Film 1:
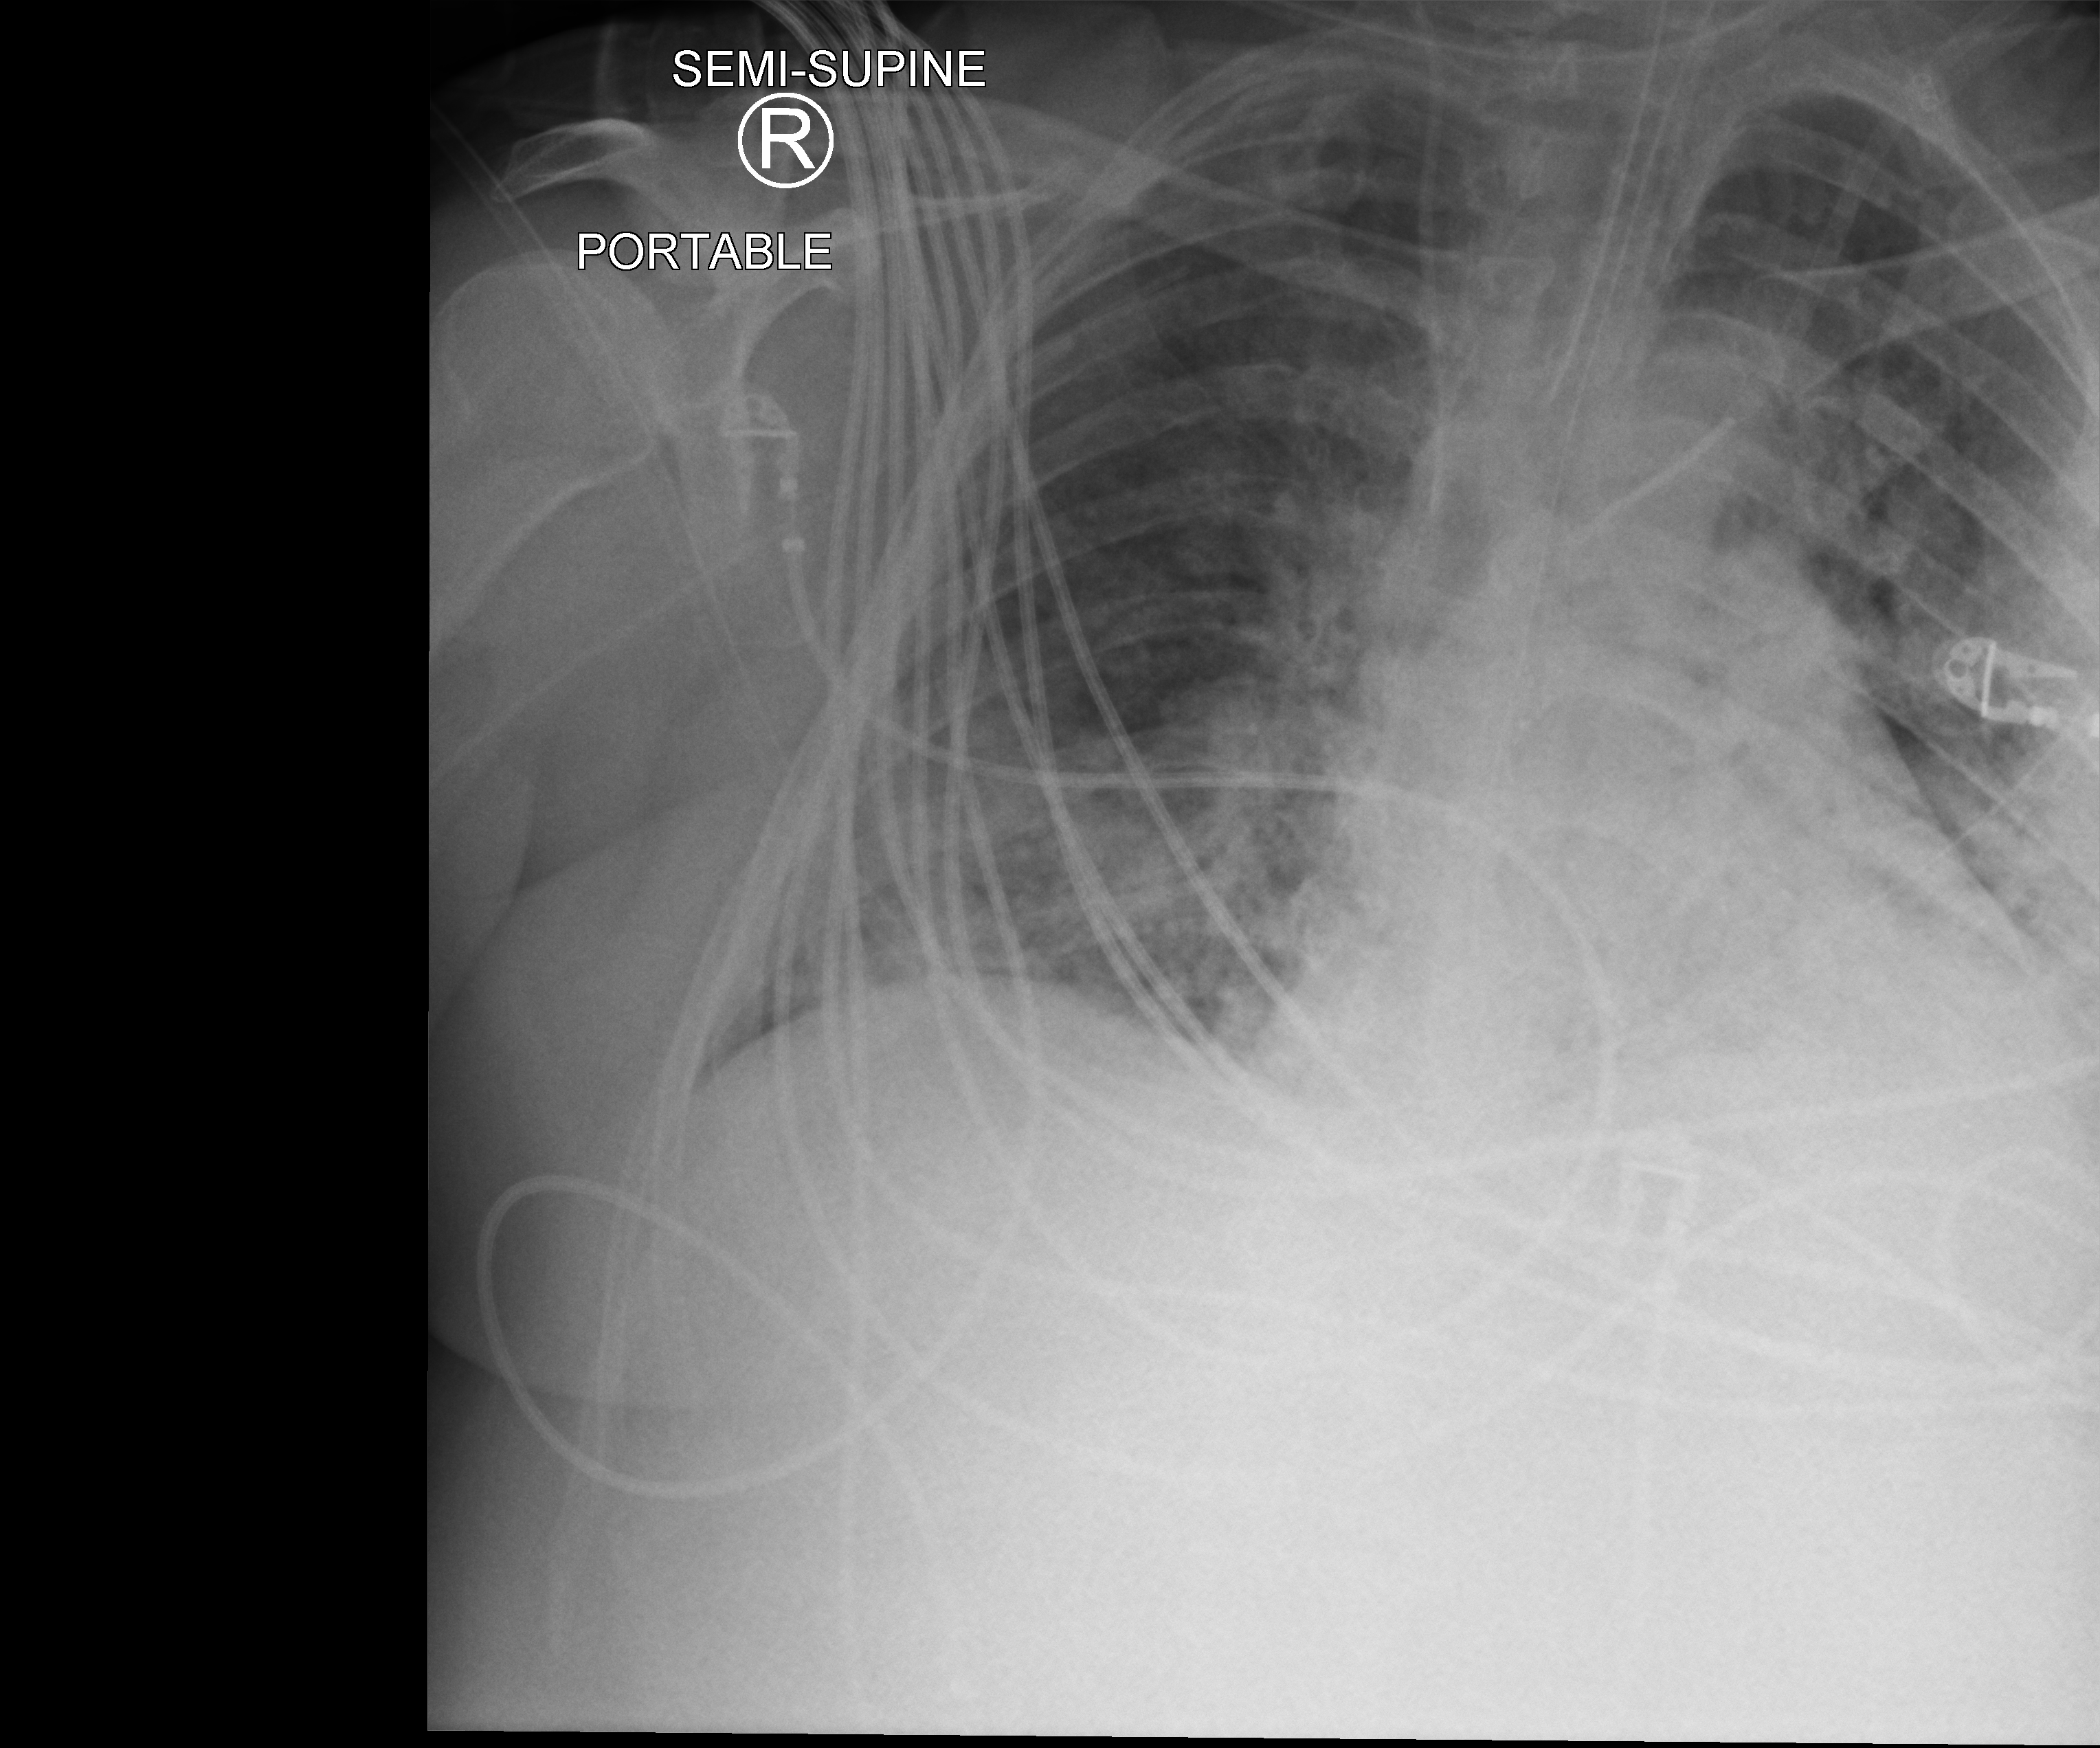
Frontal chest film.
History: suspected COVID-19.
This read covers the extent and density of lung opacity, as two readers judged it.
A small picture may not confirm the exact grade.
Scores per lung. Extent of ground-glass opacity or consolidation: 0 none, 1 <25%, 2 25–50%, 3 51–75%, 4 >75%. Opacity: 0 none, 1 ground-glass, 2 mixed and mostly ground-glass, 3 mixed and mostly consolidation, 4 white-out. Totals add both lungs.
Reader 1: extent right 2, left 2 (total 4); opacity right 2, left 3 (total 5).
Reader 2: extent right 2, left 3 (total 5); opacity right 2, left 3 (total 5).
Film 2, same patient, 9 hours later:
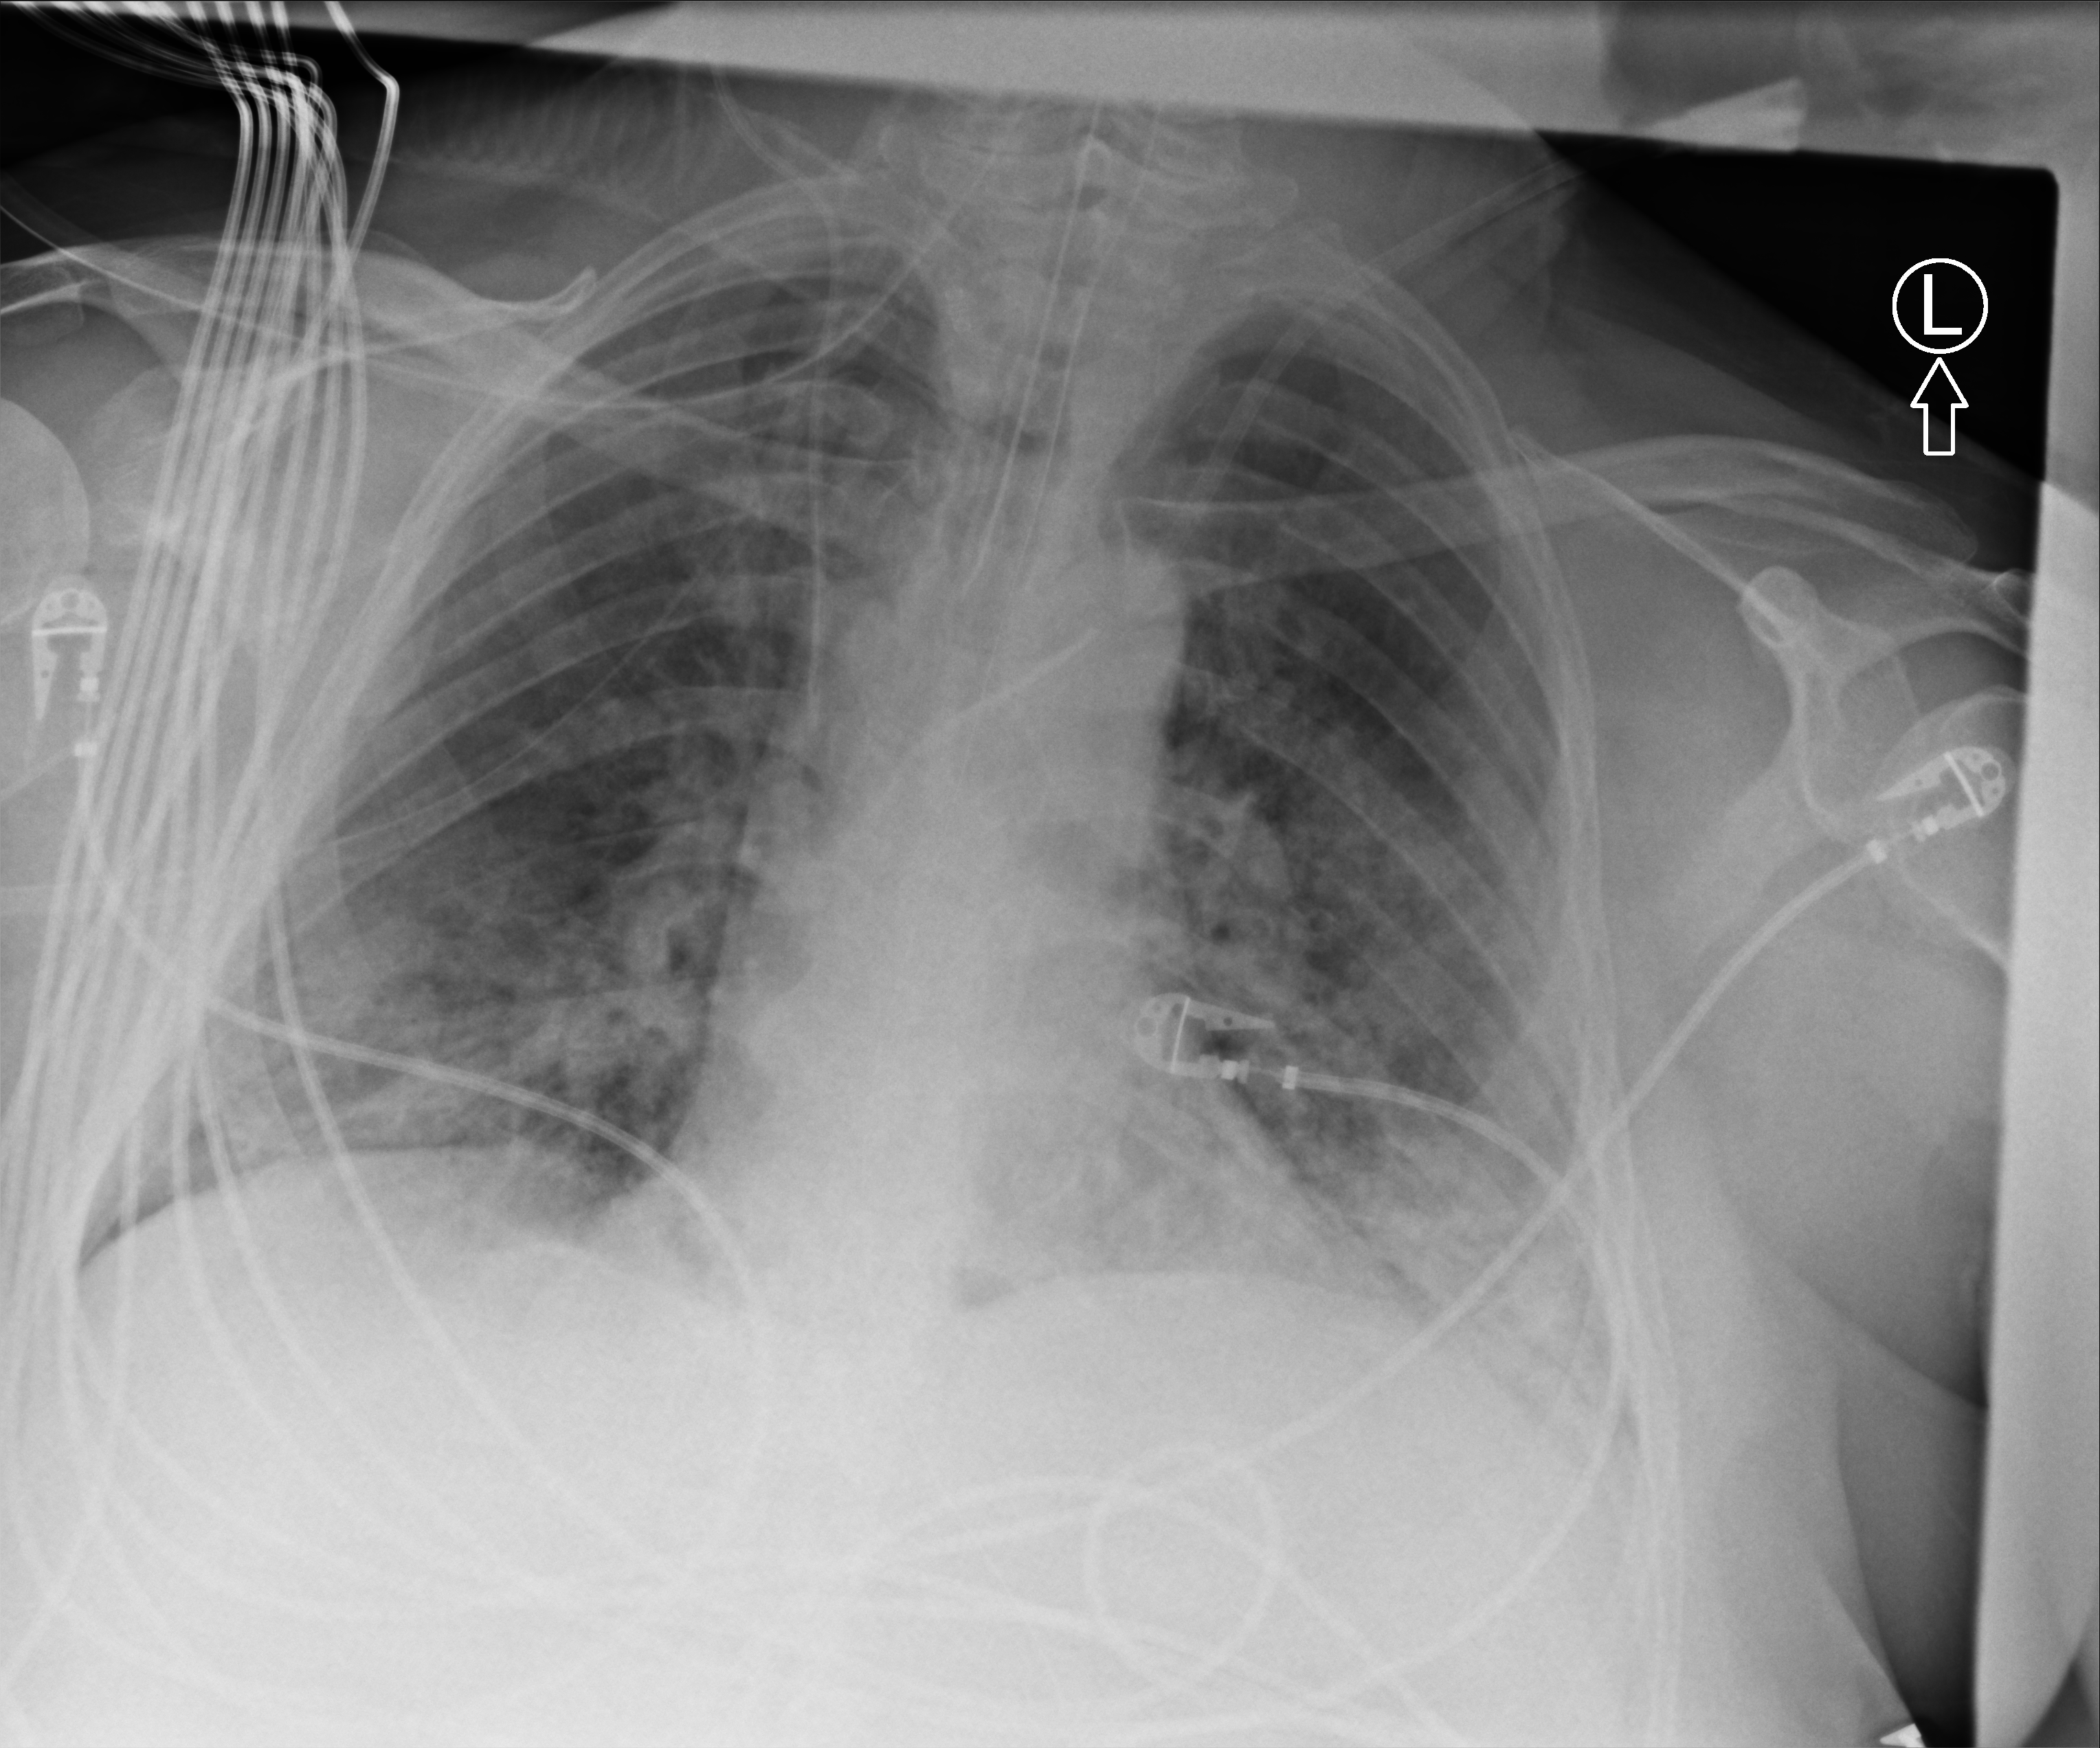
Reader 1: extent right 2, left 2 (total 4); opacity right 2, left 2 (total 4).
Reader 2: extent right 2, left 3 (total 5); opacity right 2, left 2 (total 4).
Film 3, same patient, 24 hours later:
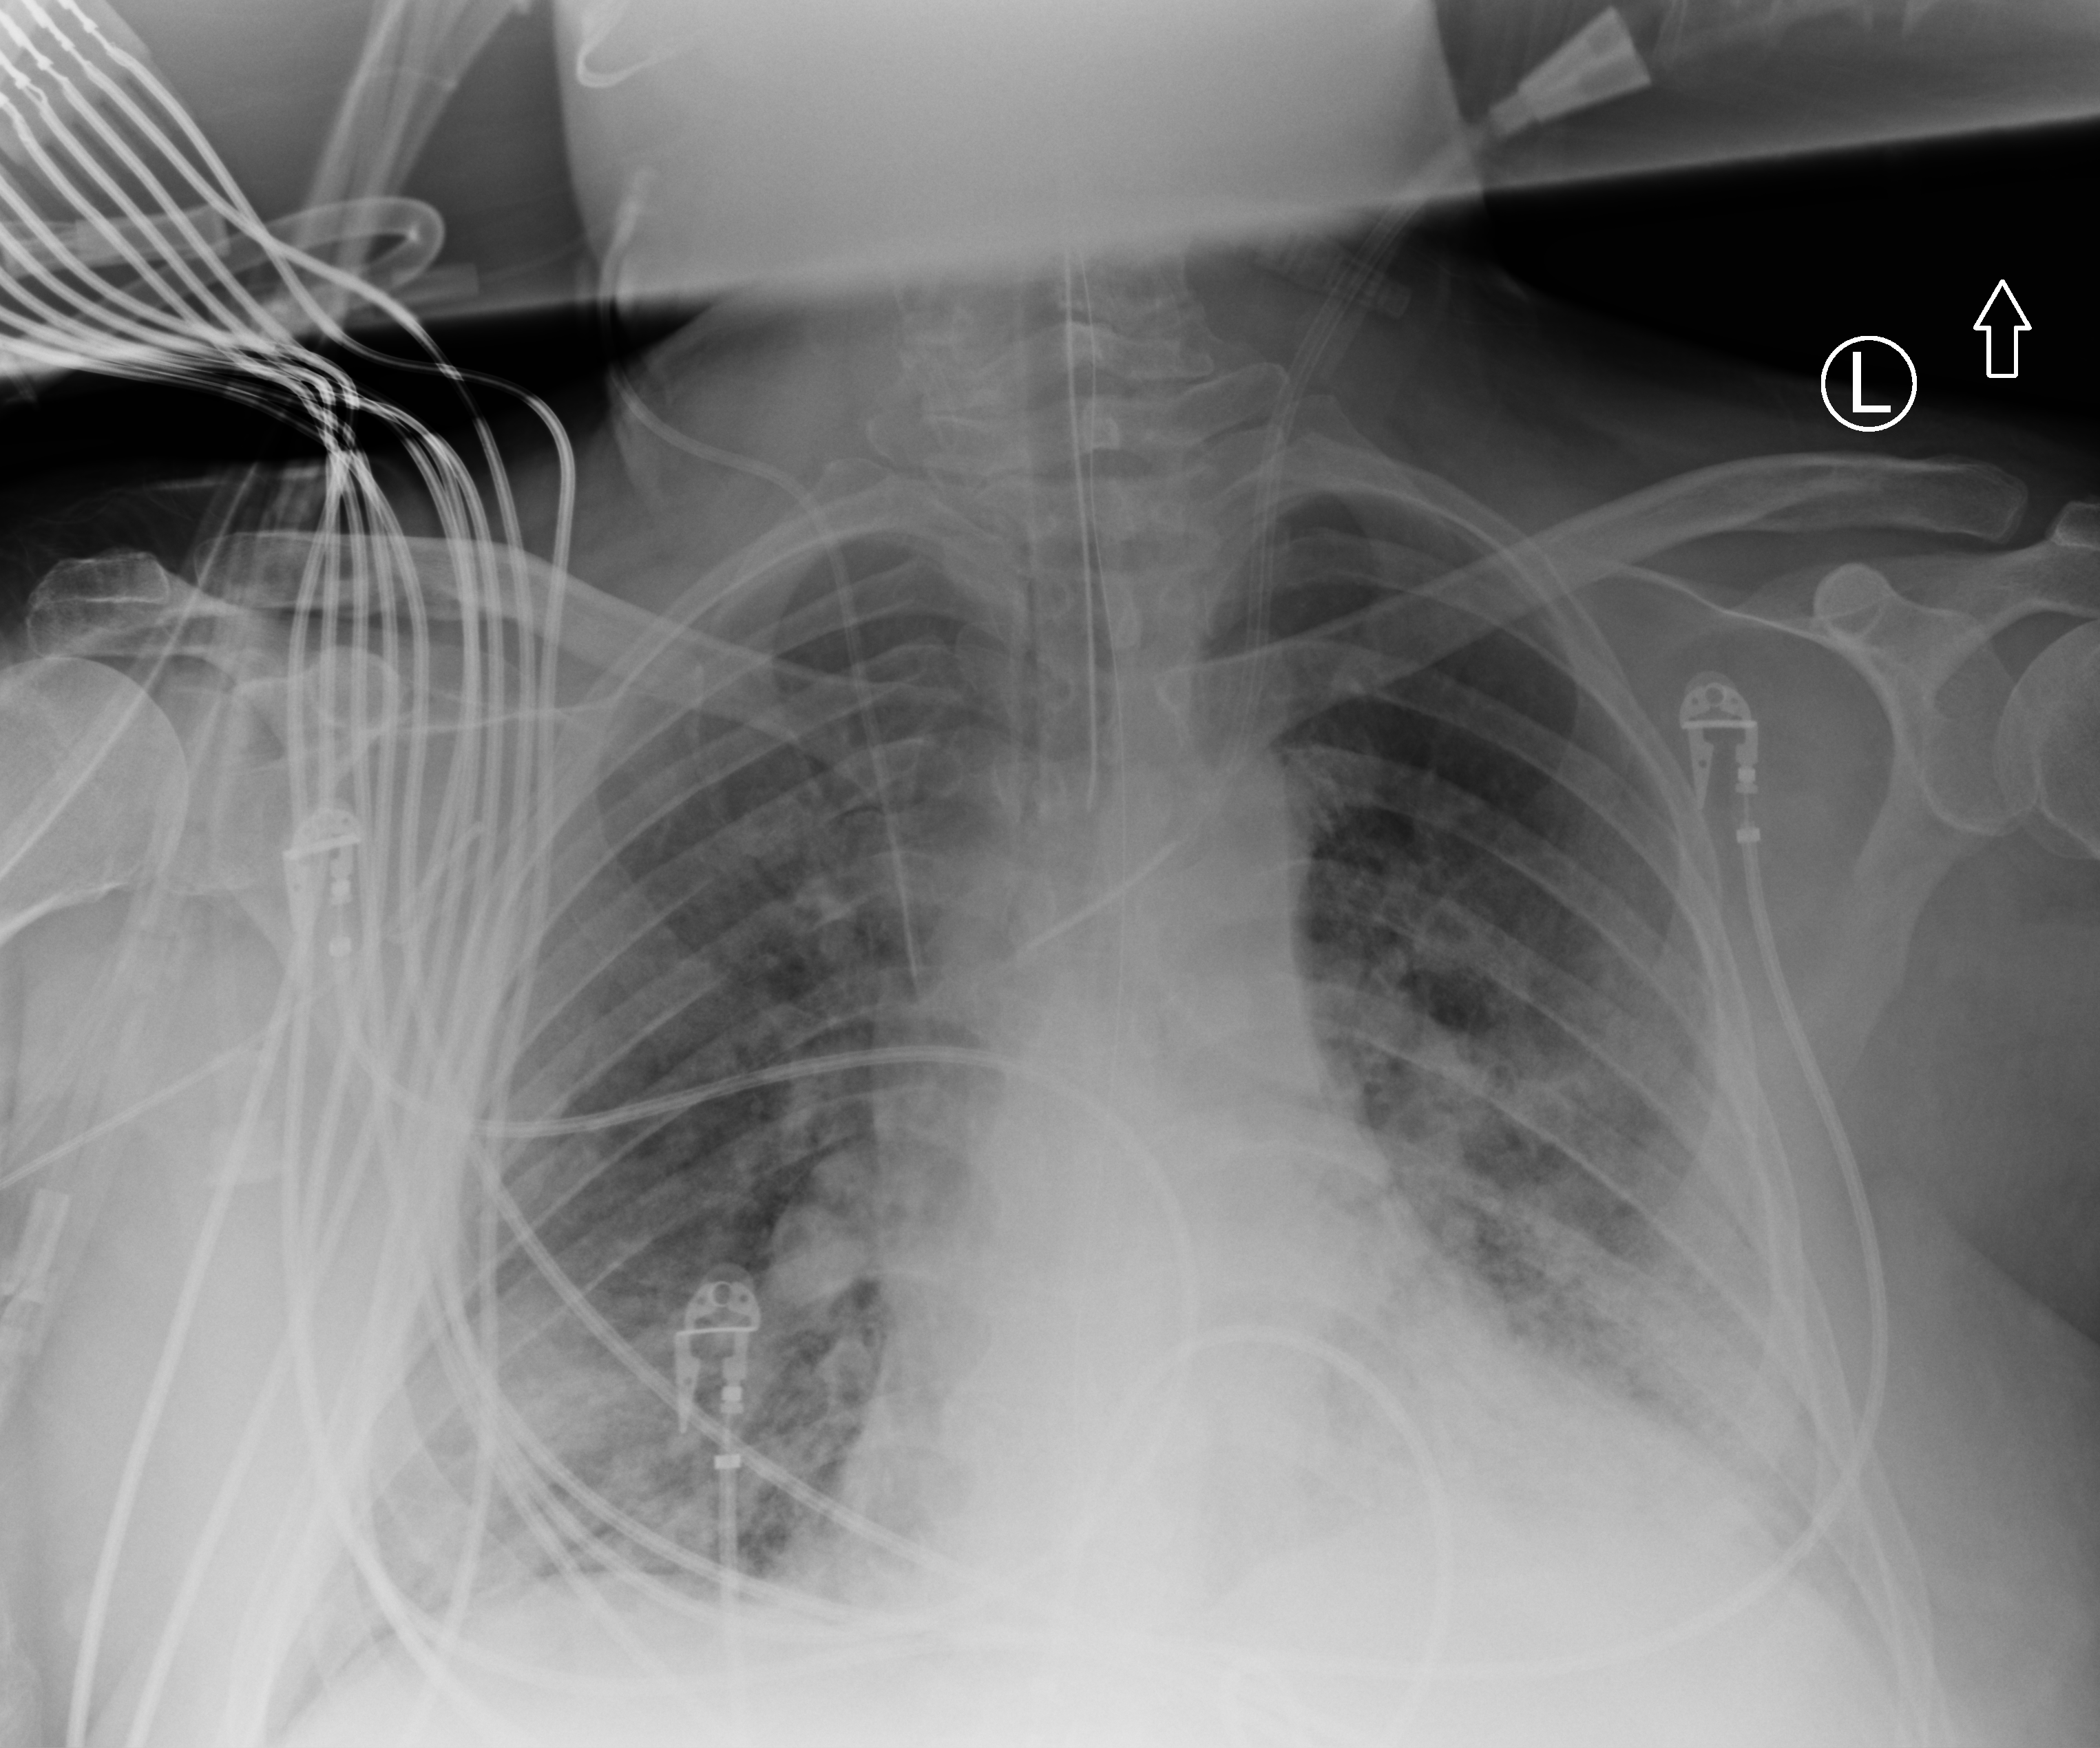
Reader 1: extent right 2, left 3 (total 5); opacity right 2, left 2 (total 4).
Reader 2: extent right 3, left 3 (total 6); opacity right 2, left 2 (total 4).
Note: rotated film.
Mean total extent rose from 4.5 of 8 on the first film to 5.5 on the last.